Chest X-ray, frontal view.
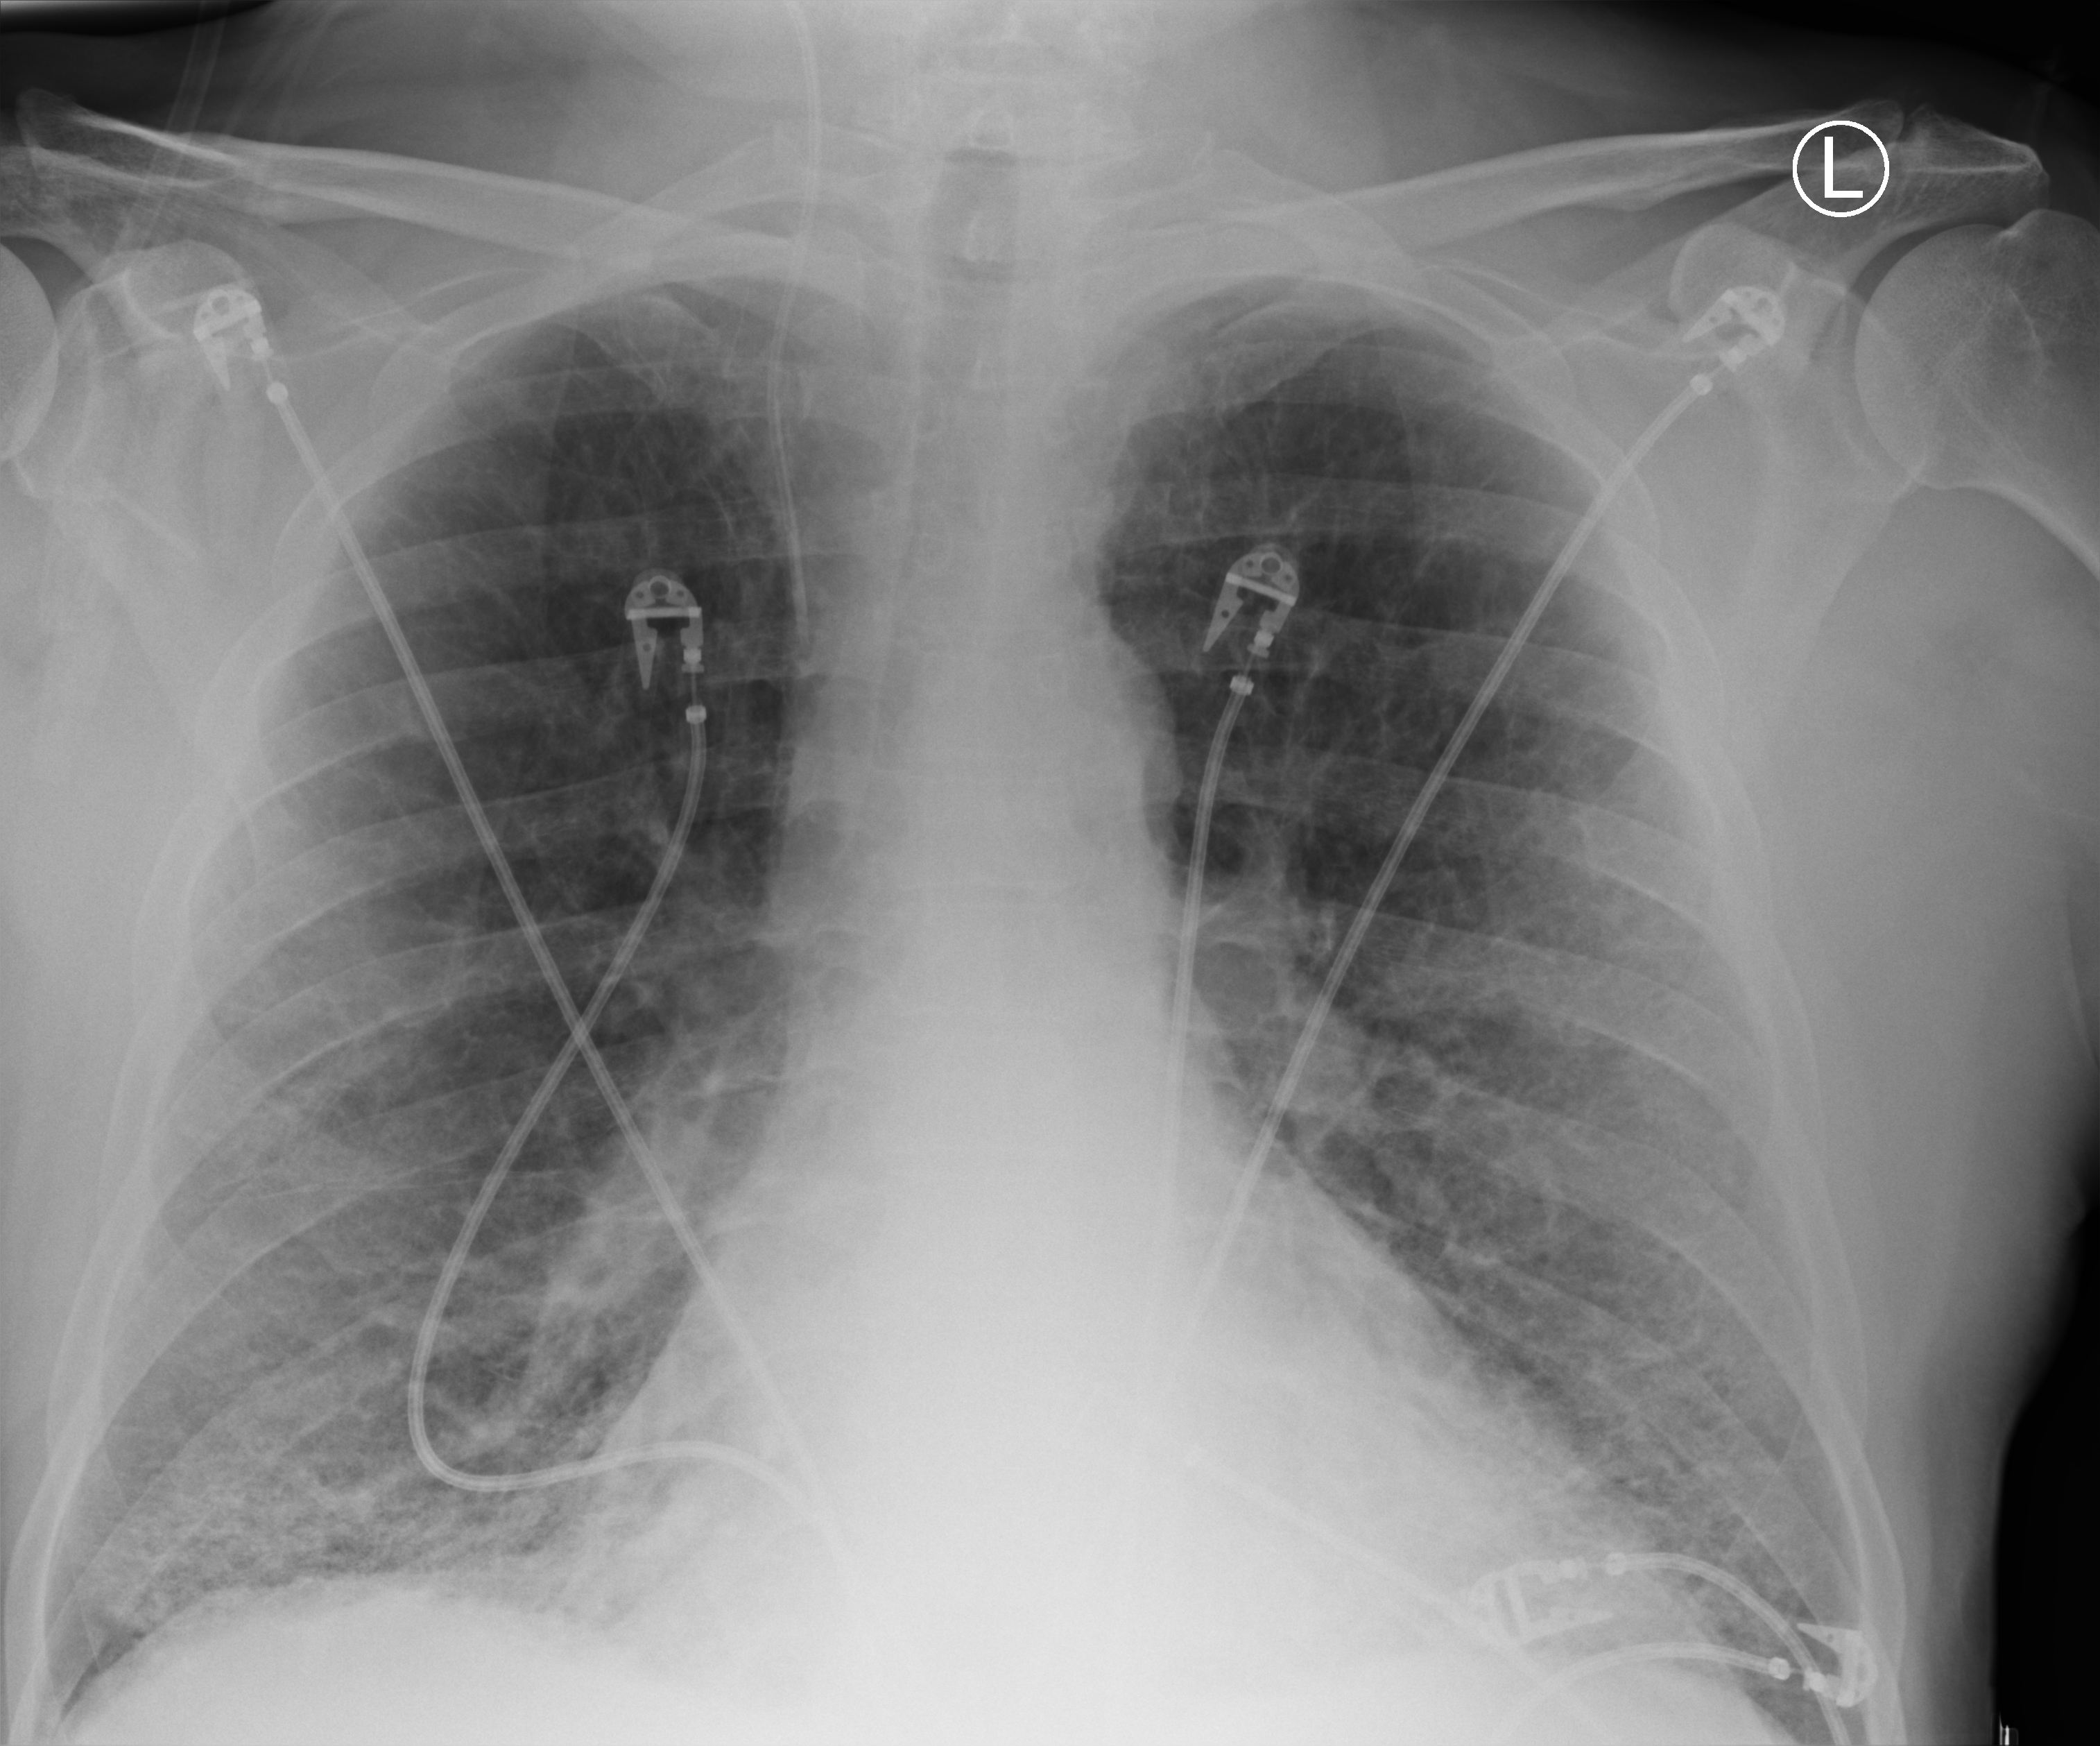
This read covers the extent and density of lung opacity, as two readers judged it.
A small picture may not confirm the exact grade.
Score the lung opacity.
Right lung: one reader saw mixed opacity, mostly ground-glass, involving 25–50%; the other saw ground-glass opacity, involving under 25%. Left lung: one reader saw mixed opacity, mostly ground-glass, involving 25–50%; the other saw ground-glass opacity, involving 25–50%.